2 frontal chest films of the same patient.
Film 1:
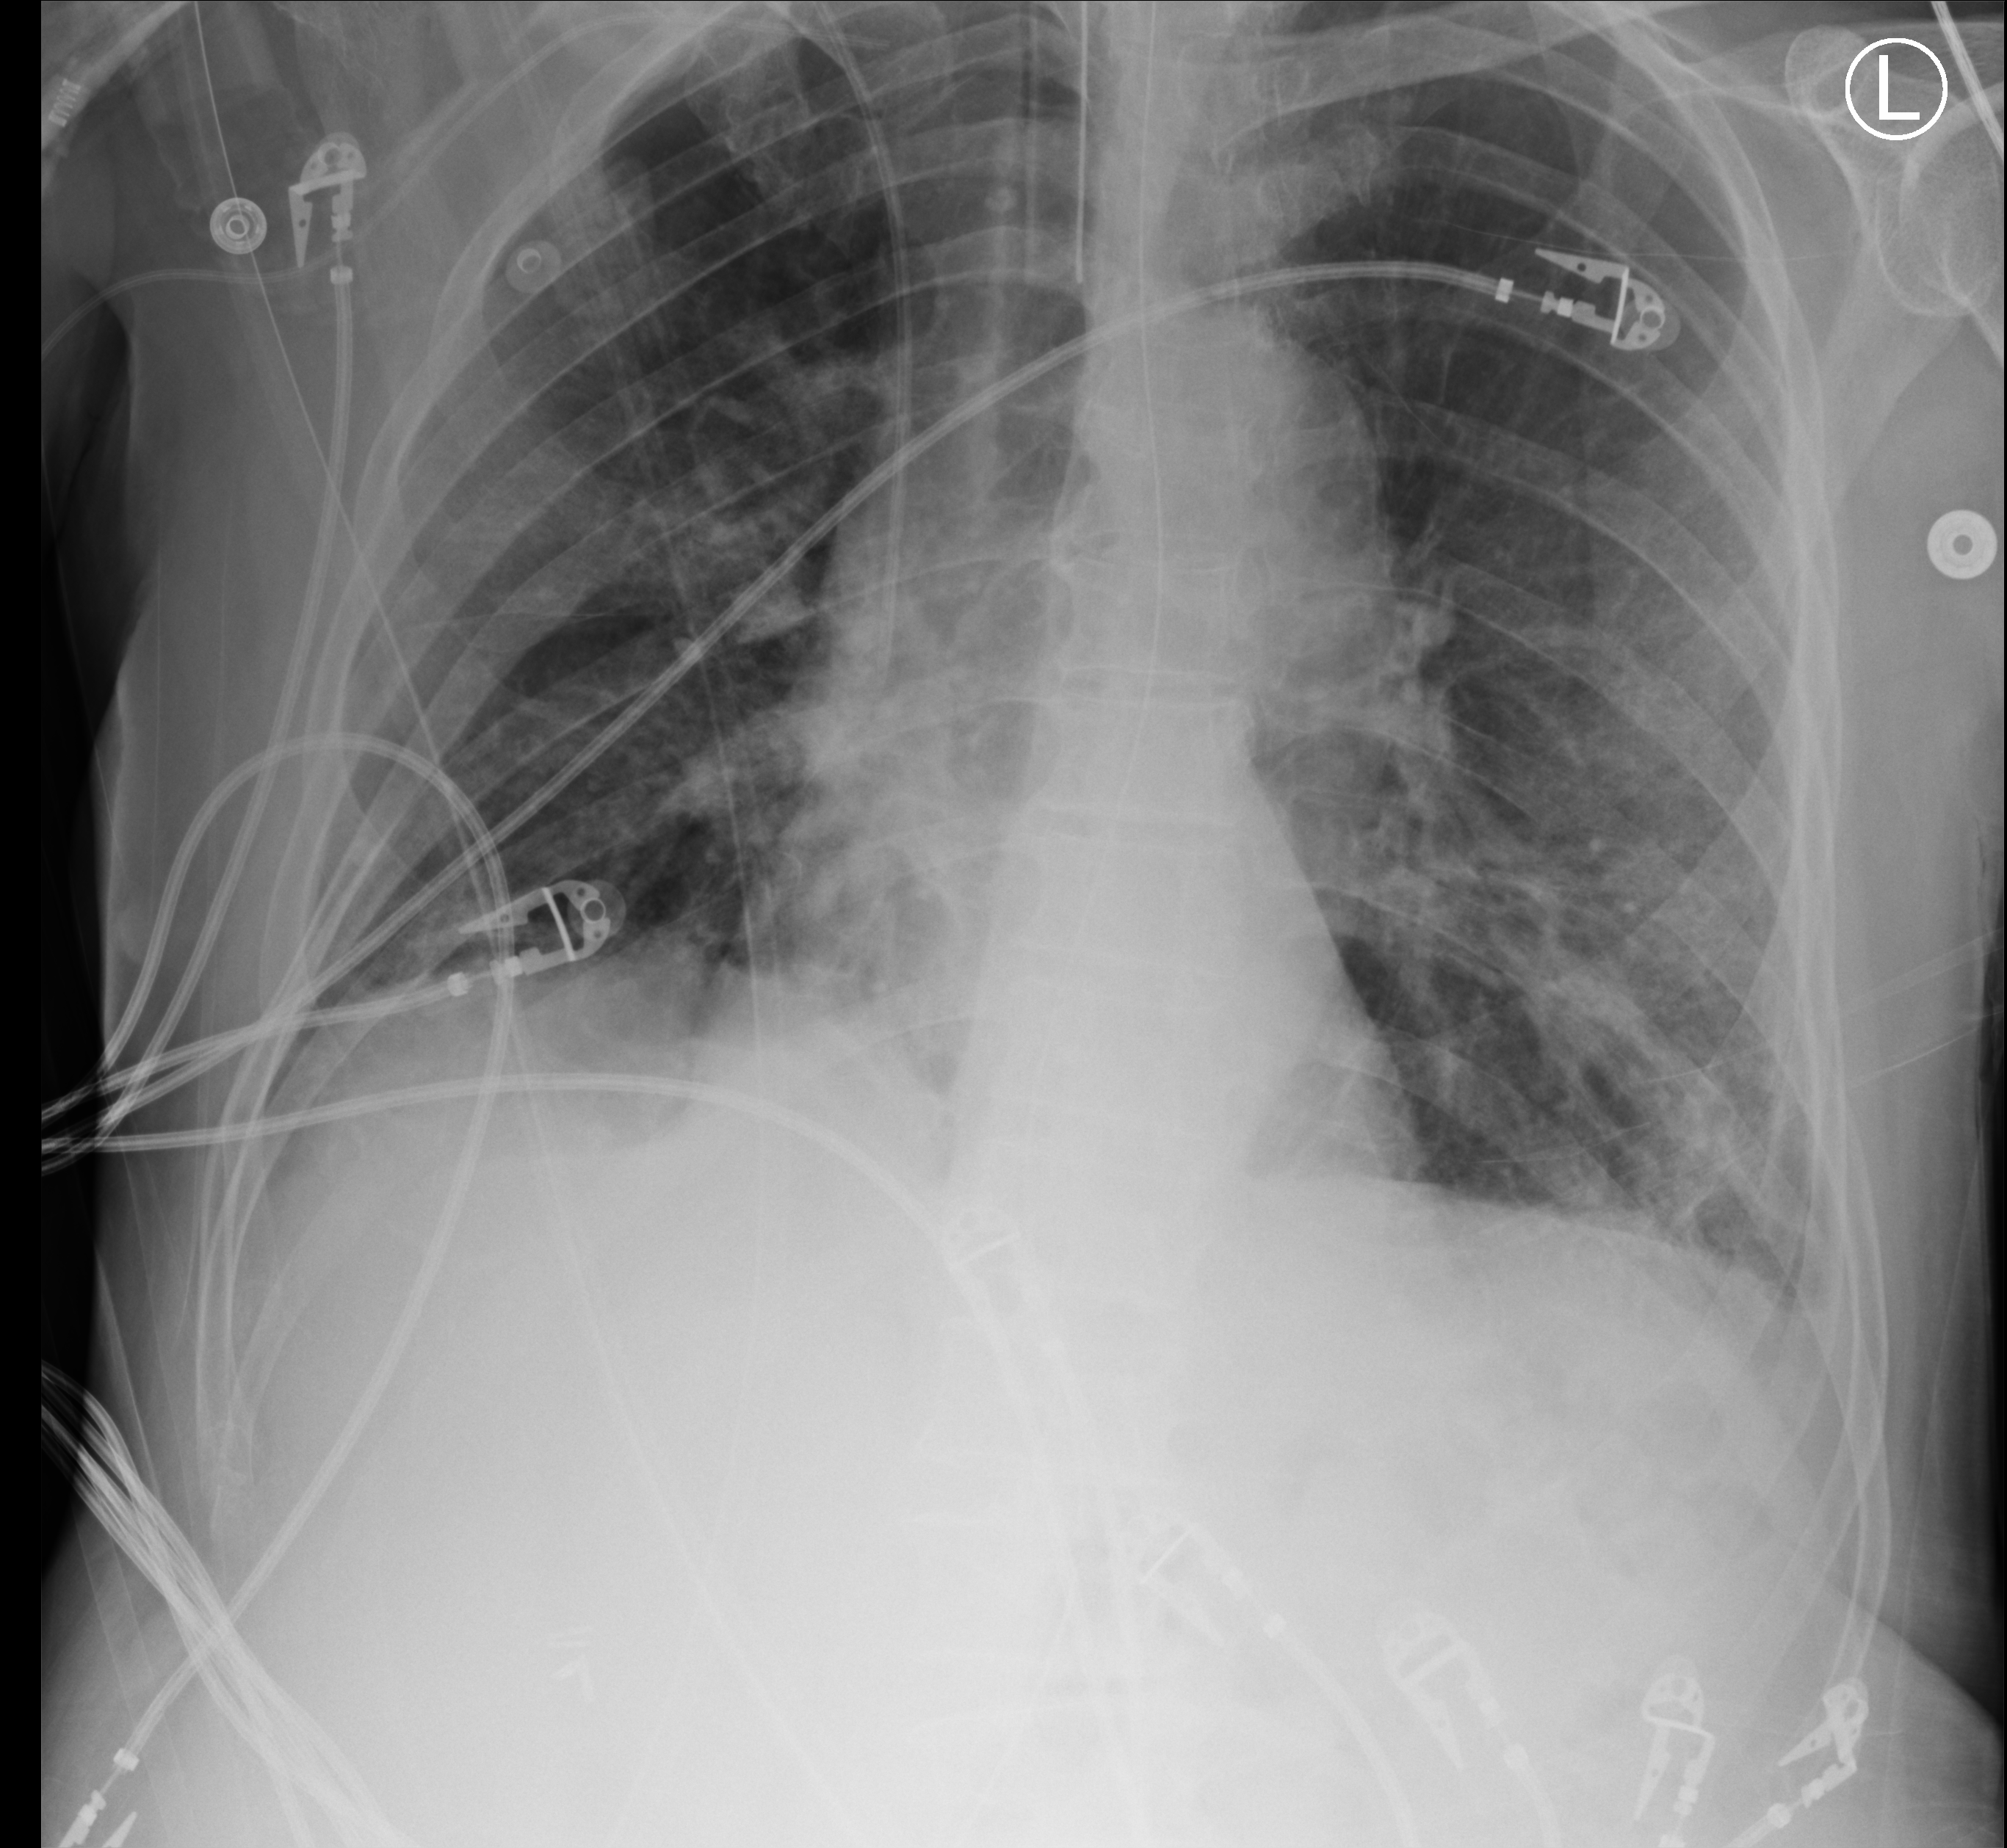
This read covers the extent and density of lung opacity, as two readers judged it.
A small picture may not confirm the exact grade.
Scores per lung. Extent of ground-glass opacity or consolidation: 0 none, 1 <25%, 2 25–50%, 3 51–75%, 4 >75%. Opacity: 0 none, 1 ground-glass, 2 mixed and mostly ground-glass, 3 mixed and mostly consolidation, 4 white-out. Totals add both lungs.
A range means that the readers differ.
Right lung extent 1–2, opacity 1; left lung extent 1–2, opacity 1. Mean totals: extent 3 of 8, opacity 2 of 8.
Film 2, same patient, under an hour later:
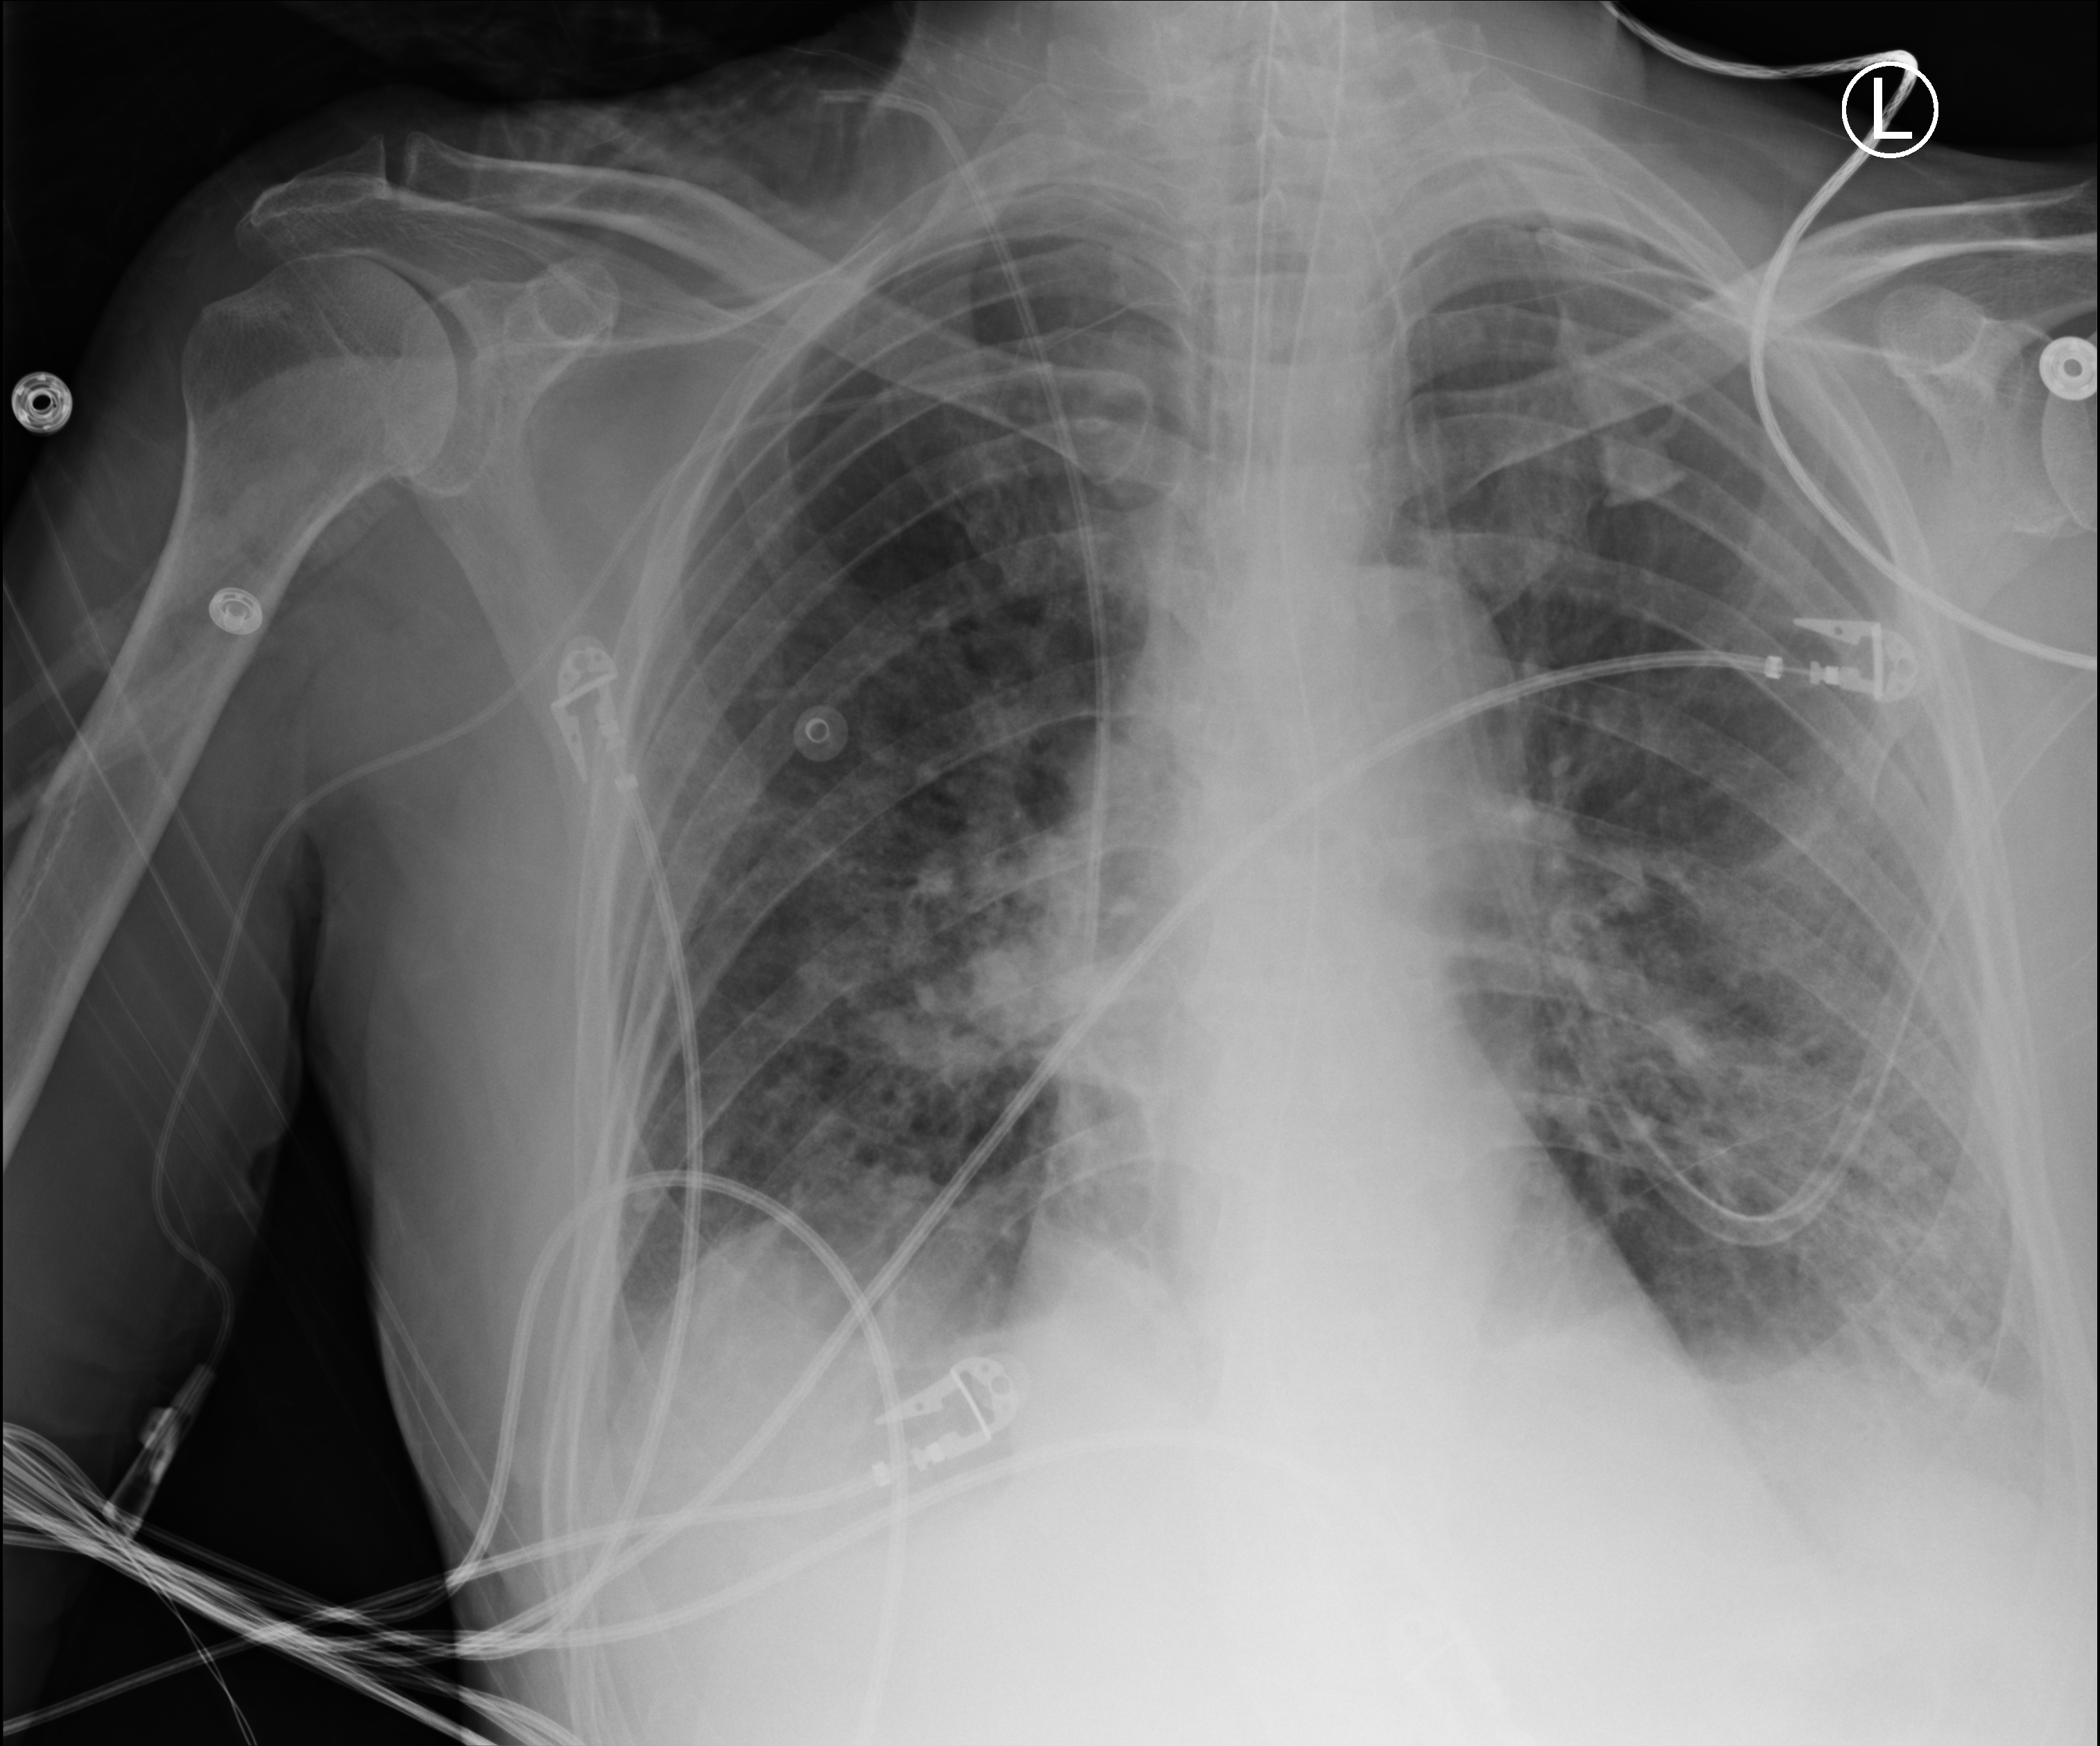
Right lung extent 2, opacity 1–2; left lung extent 2, opacity 1–2. Mean totals: extent 4 of 8, opacity 3 of 8.
Mean total extent rose from 3 of 8 on the first film to 4 on the last.